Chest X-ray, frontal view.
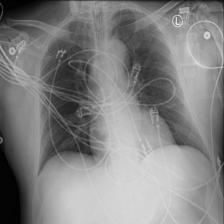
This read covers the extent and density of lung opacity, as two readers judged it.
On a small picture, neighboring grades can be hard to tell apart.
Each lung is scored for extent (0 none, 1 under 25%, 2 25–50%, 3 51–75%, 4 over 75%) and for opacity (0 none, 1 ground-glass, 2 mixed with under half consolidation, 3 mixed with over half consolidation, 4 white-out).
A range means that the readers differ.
Right lung extent 0, opacity 0; left lung extent 0, opacity 0. Mean totals: extent 0 of 8, opacity 0 of 8.